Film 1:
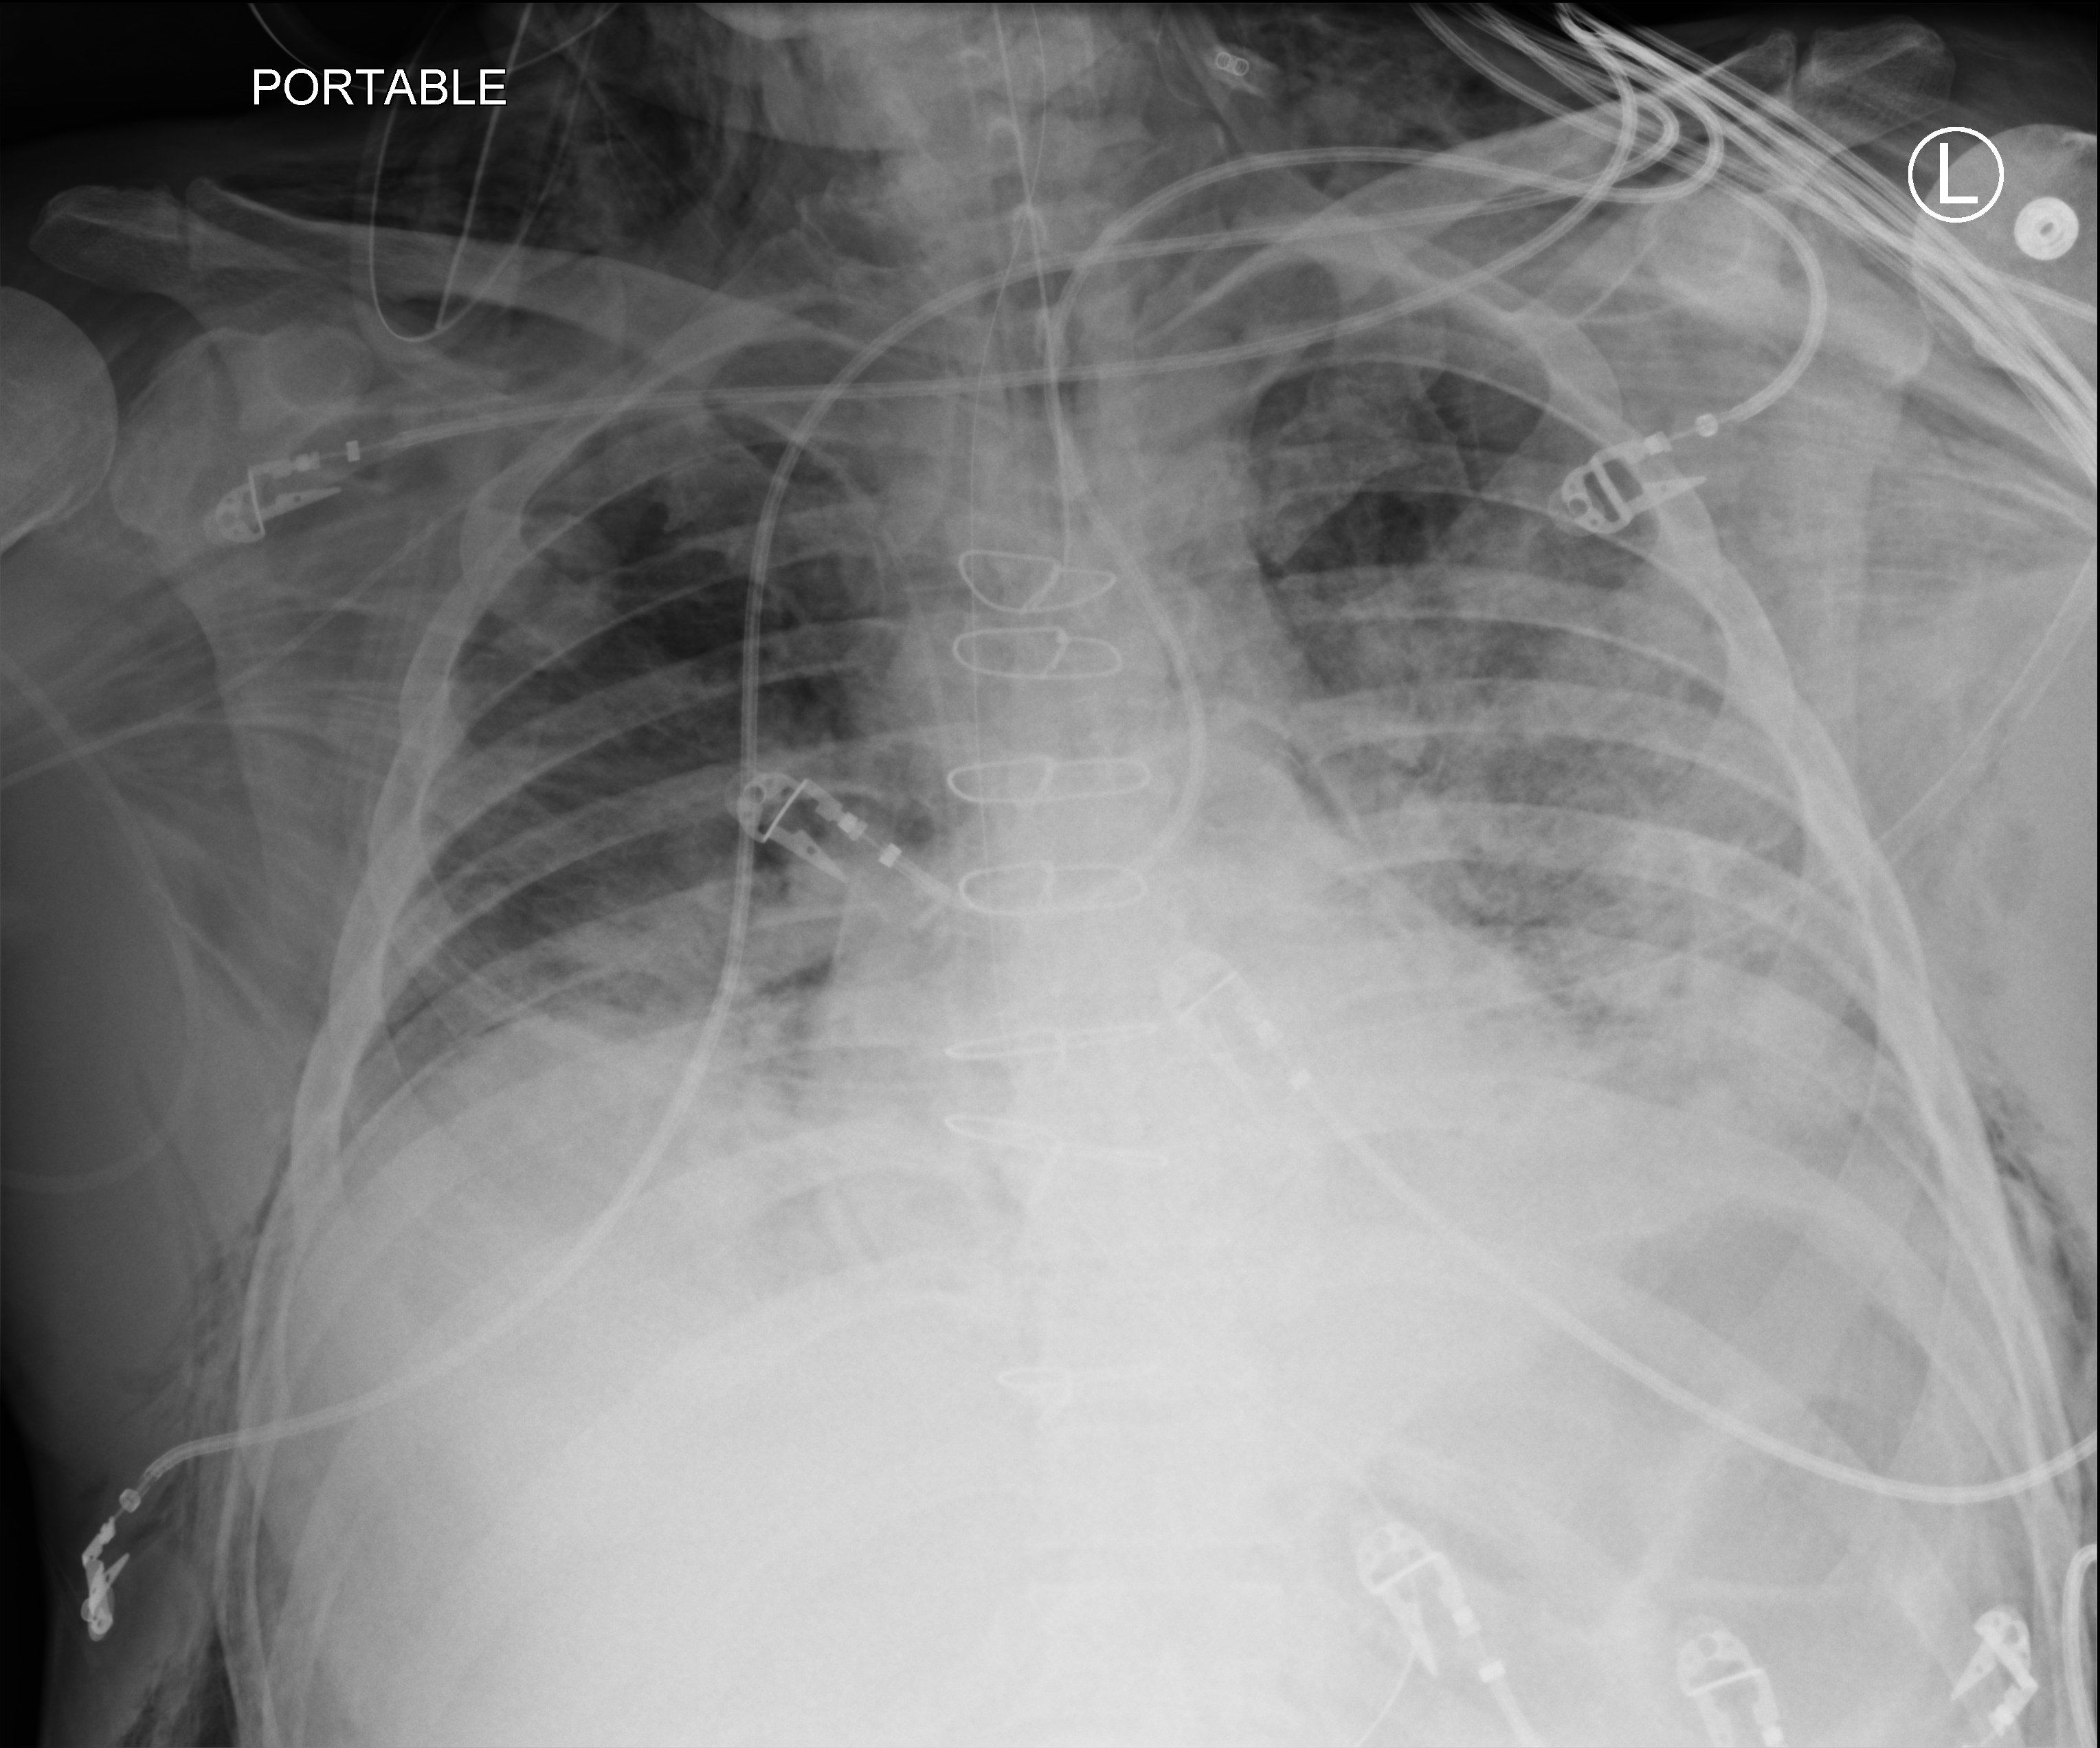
Chest X-ray, frontal view.
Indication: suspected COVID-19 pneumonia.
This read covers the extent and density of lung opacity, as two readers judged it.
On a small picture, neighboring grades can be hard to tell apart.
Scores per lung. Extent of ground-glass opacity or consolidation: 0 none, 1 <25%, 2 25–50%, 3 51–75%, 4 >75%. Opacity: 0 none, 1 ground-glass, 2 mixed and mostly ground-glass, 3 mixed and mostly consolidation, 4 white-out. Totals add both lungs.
Reader 1: extent right 2, left 3 (total 5); opacity right 1, left 3 (total 4).
Reader 2: extent right 3, left 4 (total 7); opacity right 2, left 3 (total 5).
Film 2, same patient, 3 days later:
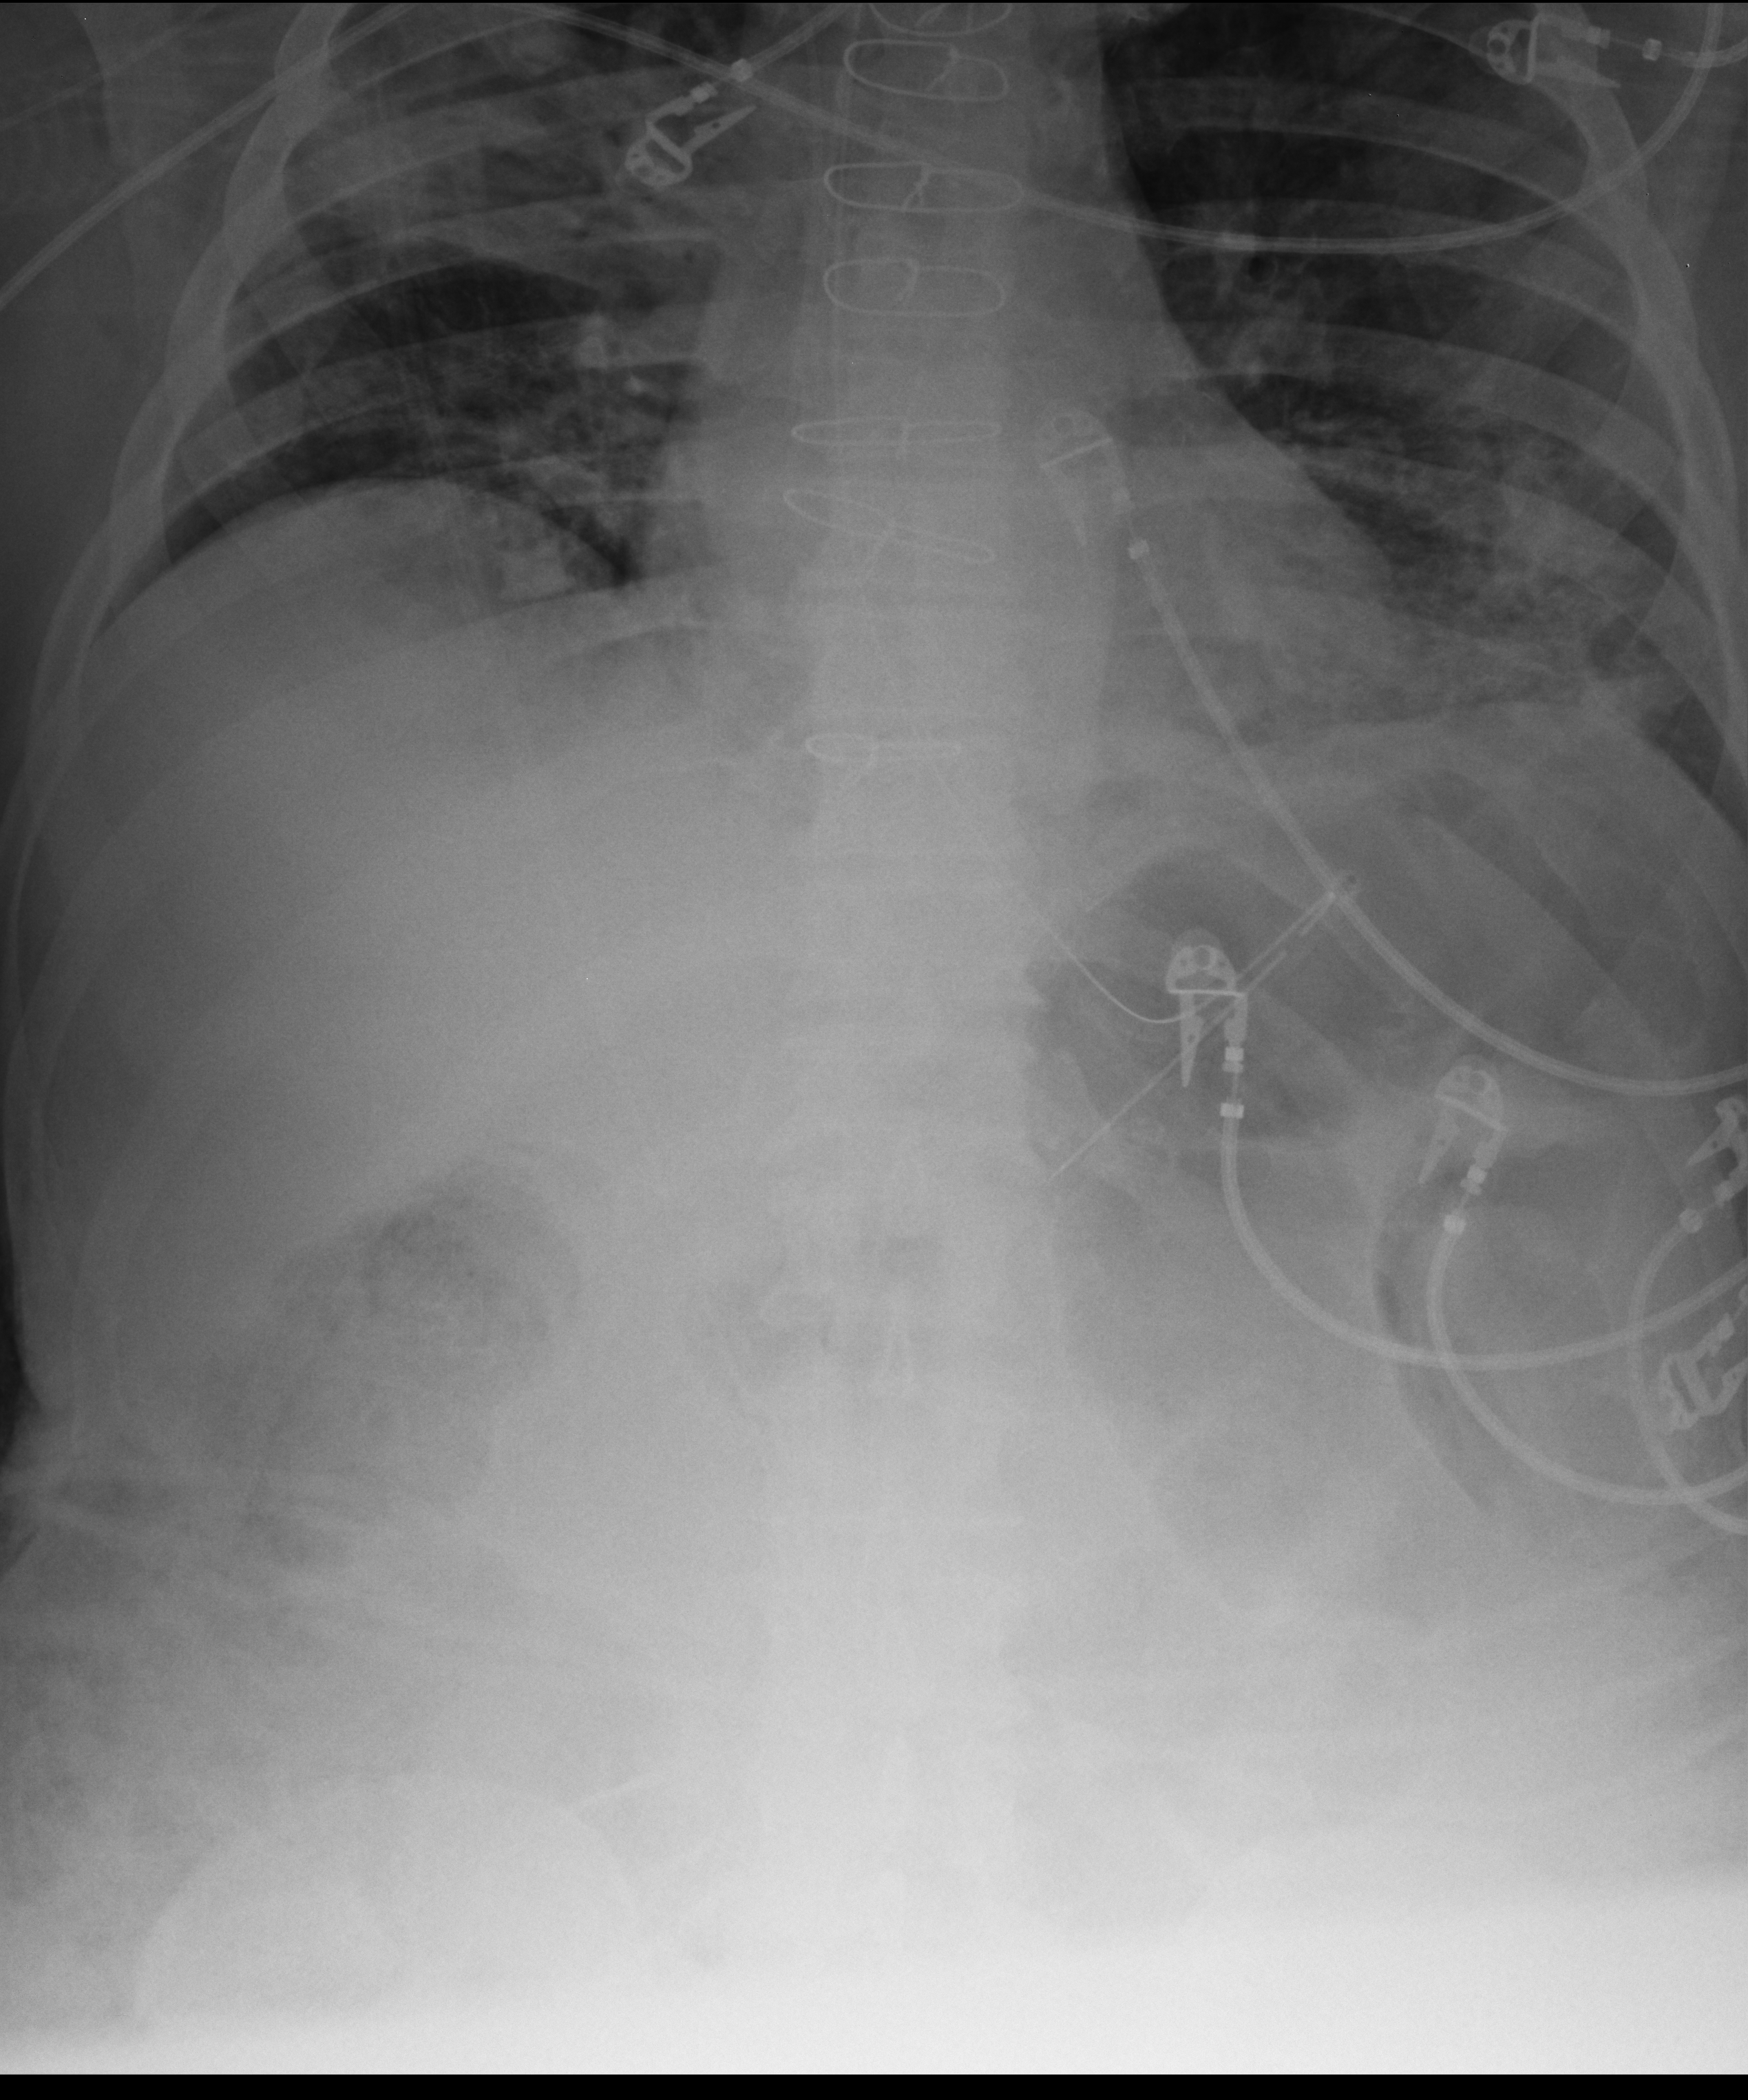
Reader 1: extent right 2, left 2 (total 4); opacity right 2, left 2 (total 4).
Reader 2: extent right 3, left 3 (total 6); opacity right 2, left 2 (total 4).
From the first film to the last, mean total extent fell from 6 to 5 of 8.